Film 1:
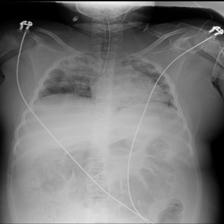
Frontal chest film.
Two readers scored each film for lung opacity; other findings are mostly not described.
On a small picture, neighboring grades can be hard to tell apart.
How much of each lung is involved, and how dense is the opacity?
Right lung: mixed opacity, mostly consolidation, involving 51–100% (readers differ). Left lung: mixed opacity, mostly ground-glass, involving 51–100% (readers differ).
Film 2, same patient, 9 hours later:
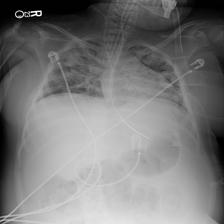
Right lung: mixed opacity, mostly consolidation, involving over 75%. Left lung: mixed opacity, mostly consolidation, involving over 75%.
From the first film to the last, mean total extent rose from 7 to 8 of 8.